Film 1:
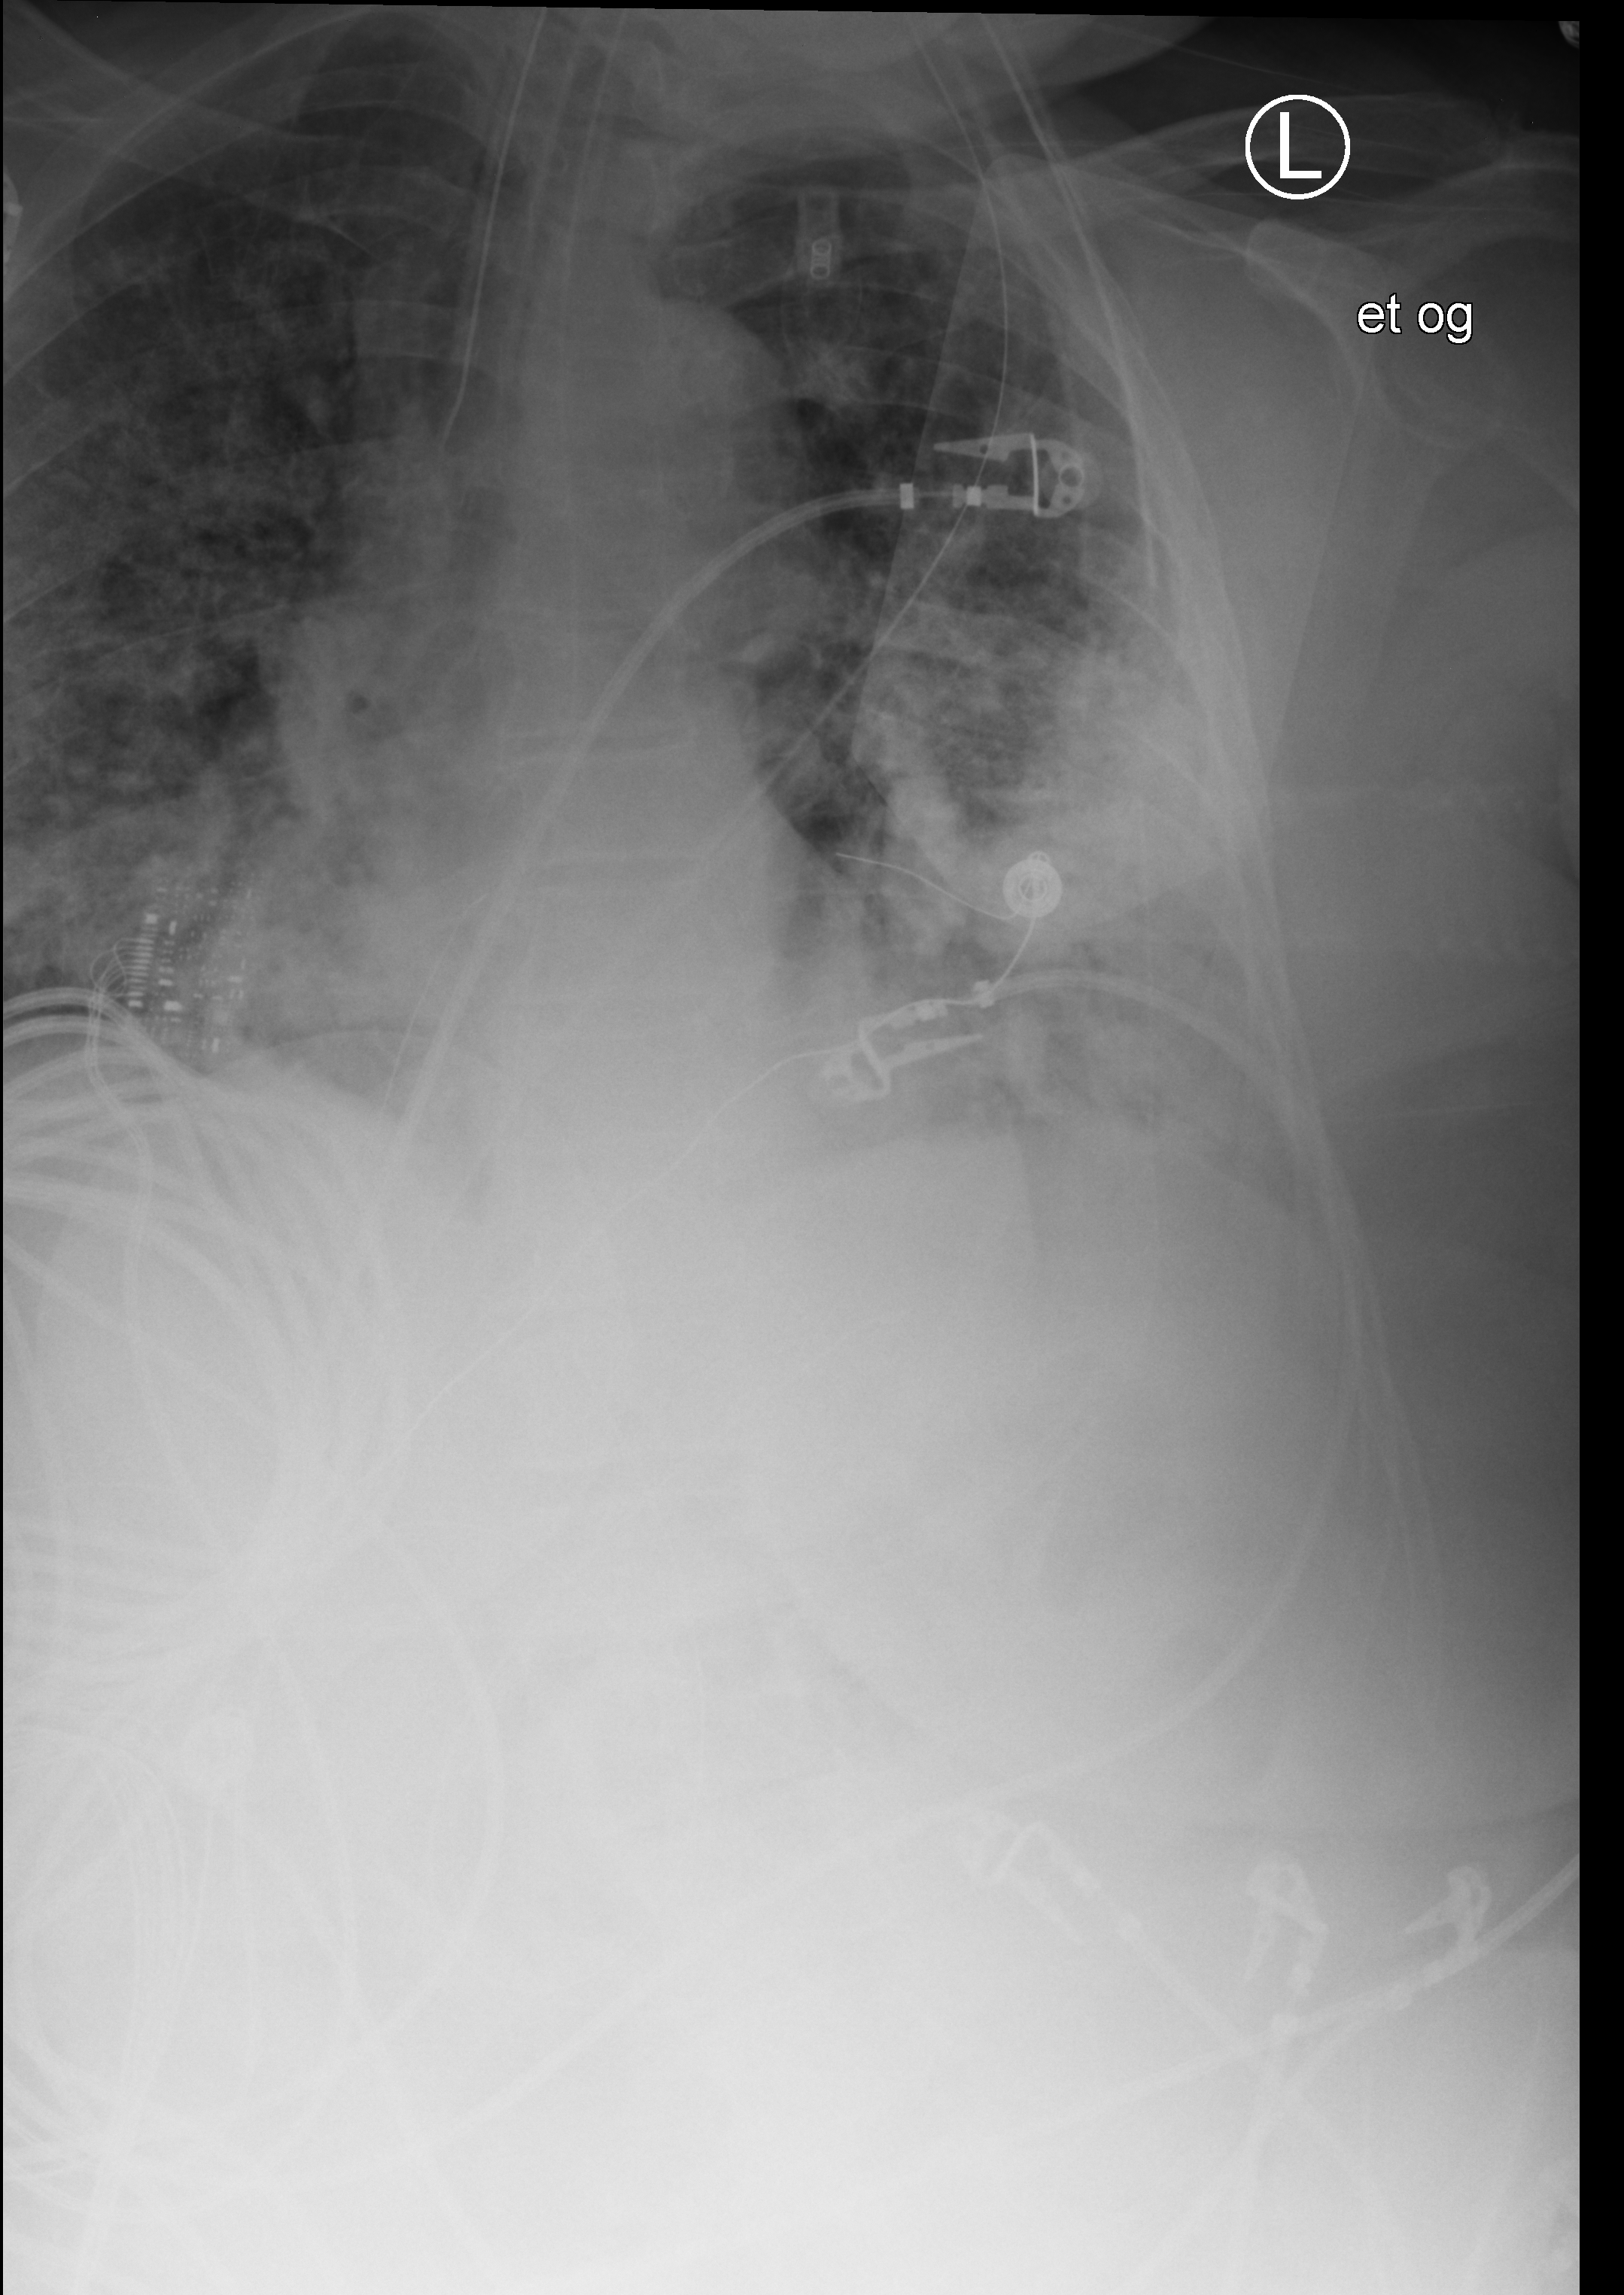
Frontal chest film.
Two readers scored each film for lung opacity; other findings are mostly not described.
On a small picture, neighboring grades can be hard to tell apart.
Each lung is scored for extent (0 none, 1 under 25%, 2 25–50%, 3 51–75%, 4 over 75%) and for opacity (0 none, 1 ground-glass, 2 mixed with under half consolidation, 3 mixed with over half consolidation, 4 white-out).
Reader 1: extent right 4, left 3 (total 7); opacity right 3, left 3 (total 6).
Reader 2: extent right 4, left 4 (total 8); opacity right 3, left 3 (total 6).
Note: lateral right lung not included.
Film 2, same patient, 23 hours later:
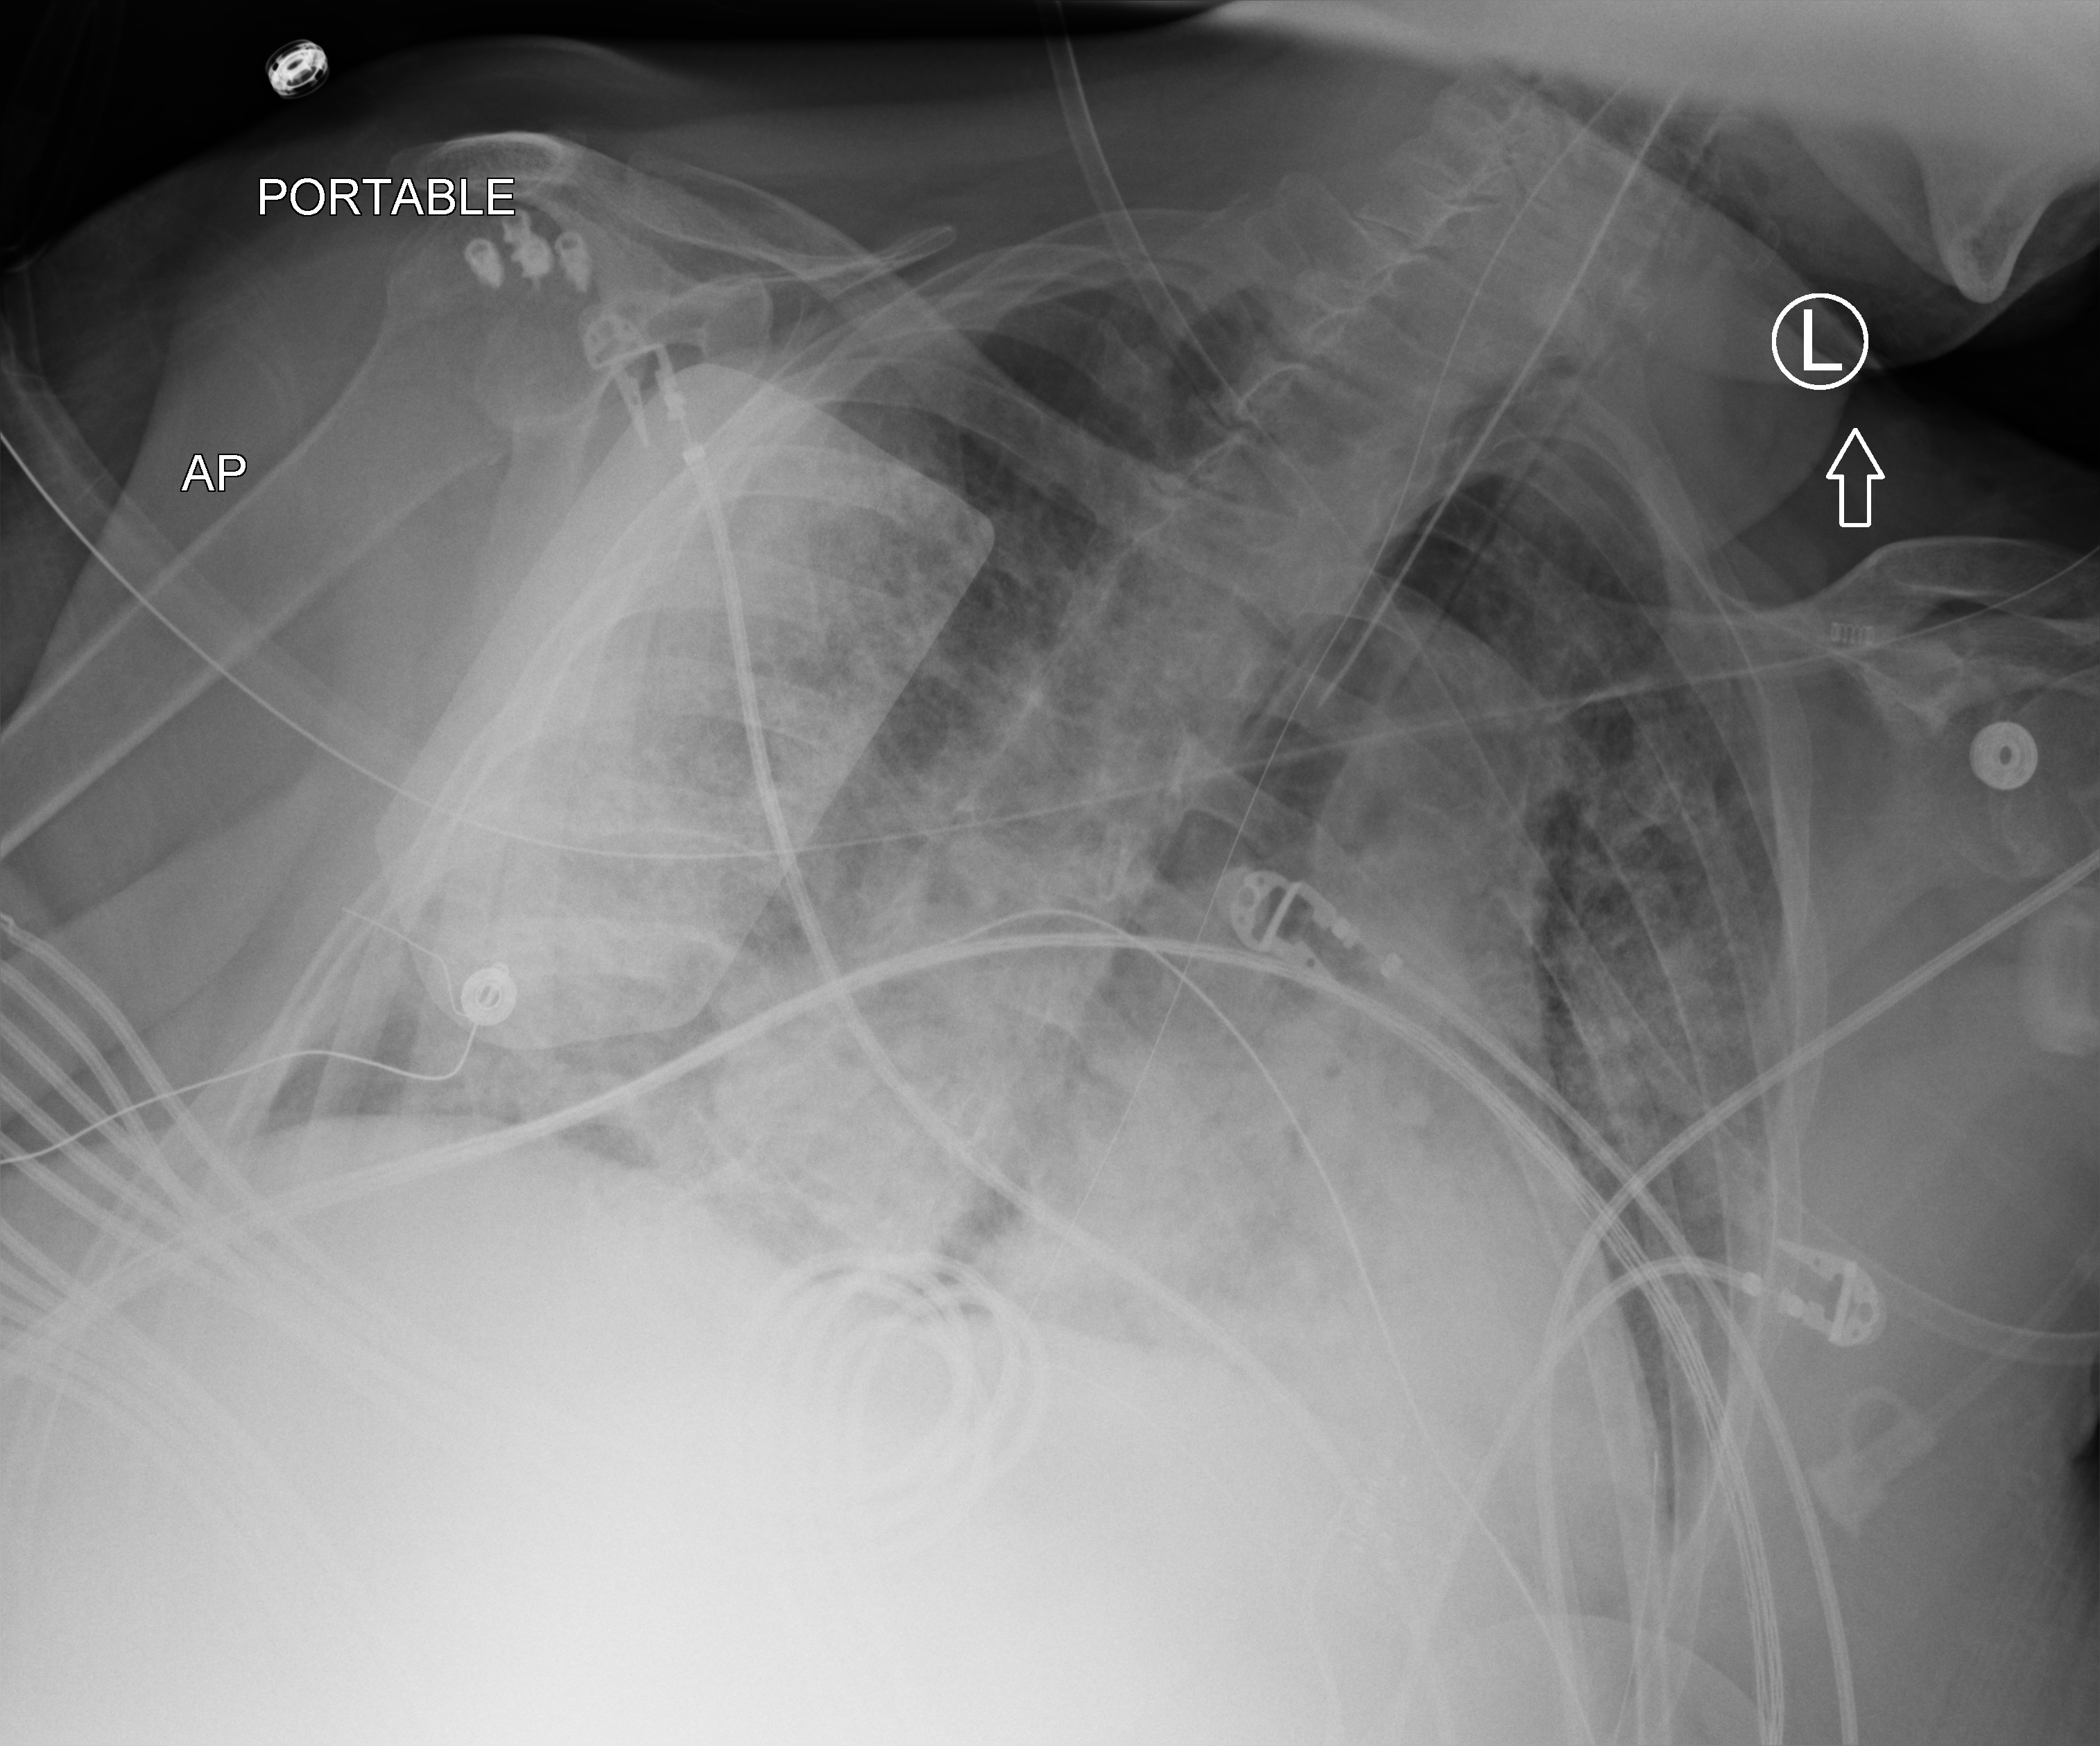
Reader 1: extent right 4, left 4 (total 8); opacity right 2, left 2 (total 4).
Reader 2: extent right 4, left 4 (total 8); opacity right 2, left 2 (total 4).
Note: pacer pads limit evaluation of the right lung; markedly rotated film.
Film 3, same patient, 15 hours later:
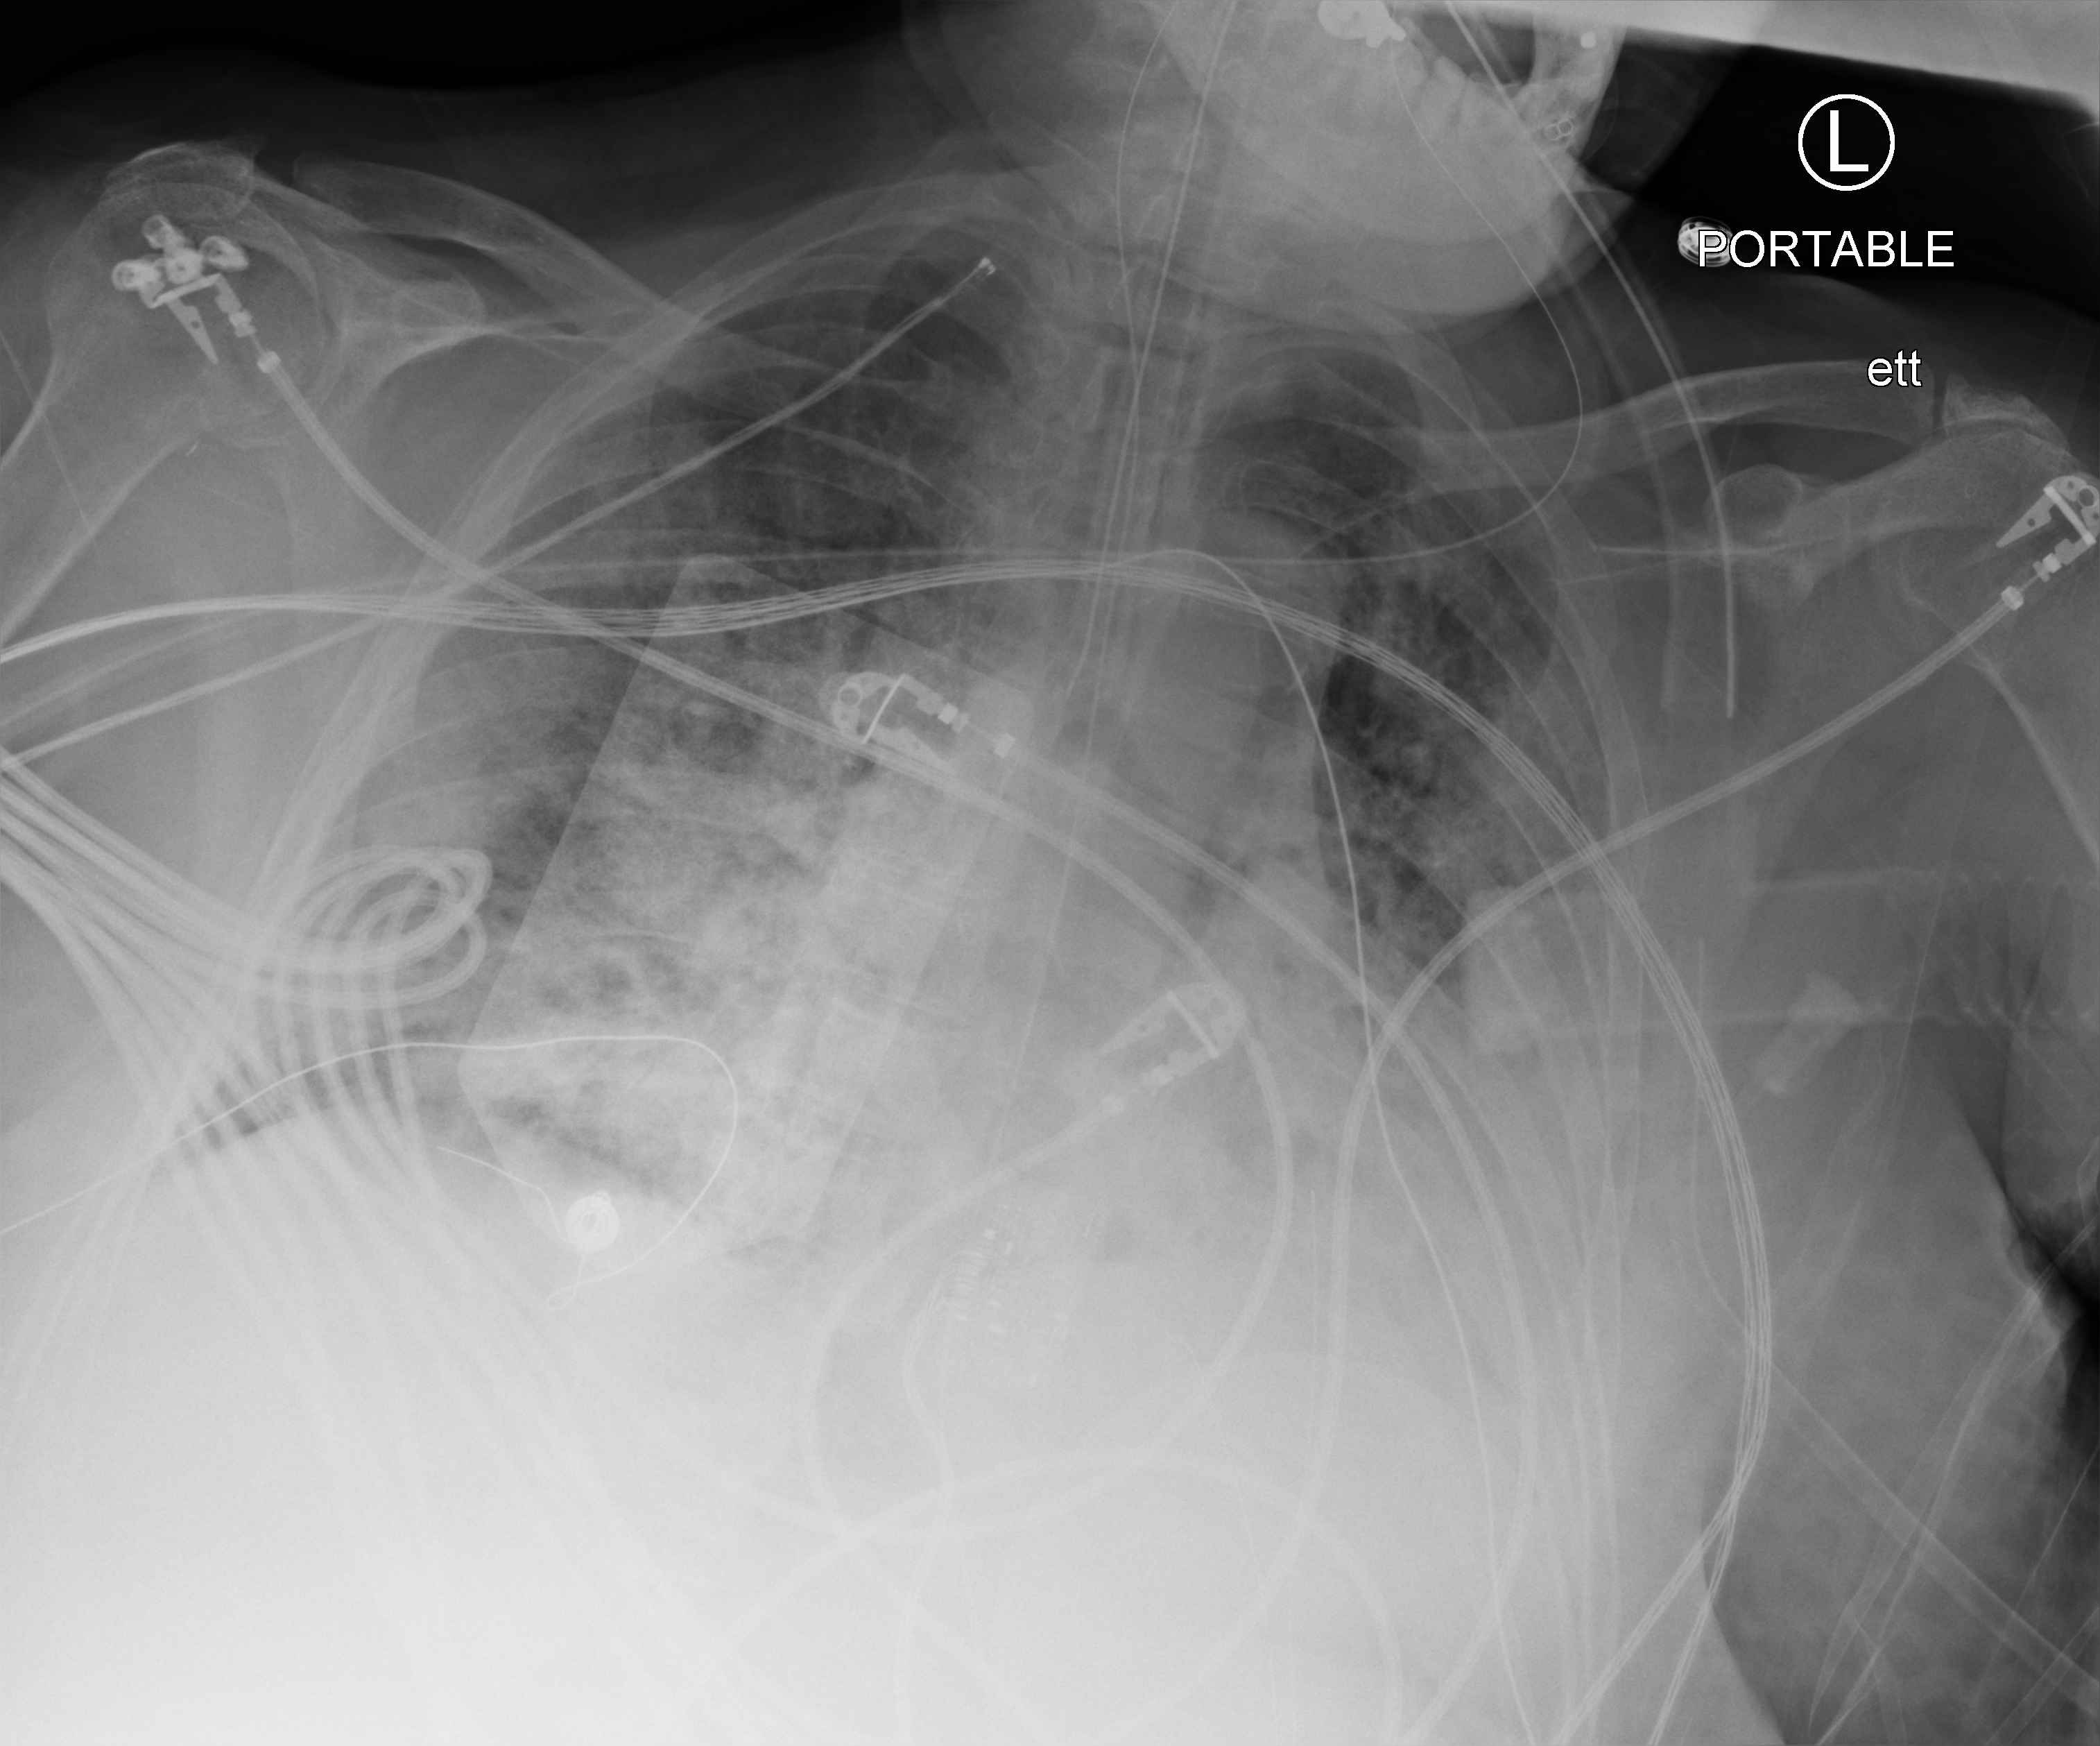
Reader 1: extent right 4, left 4 (total 8); opacity right 3, left 3 (total 6).
Reader 2: extent right 4, left 4 (total 8); opacity right 3, left 3 (total 6).
Note: rotated film.
Mean total extent rose from 7.5 of 8 on the first film to 8 on the last.